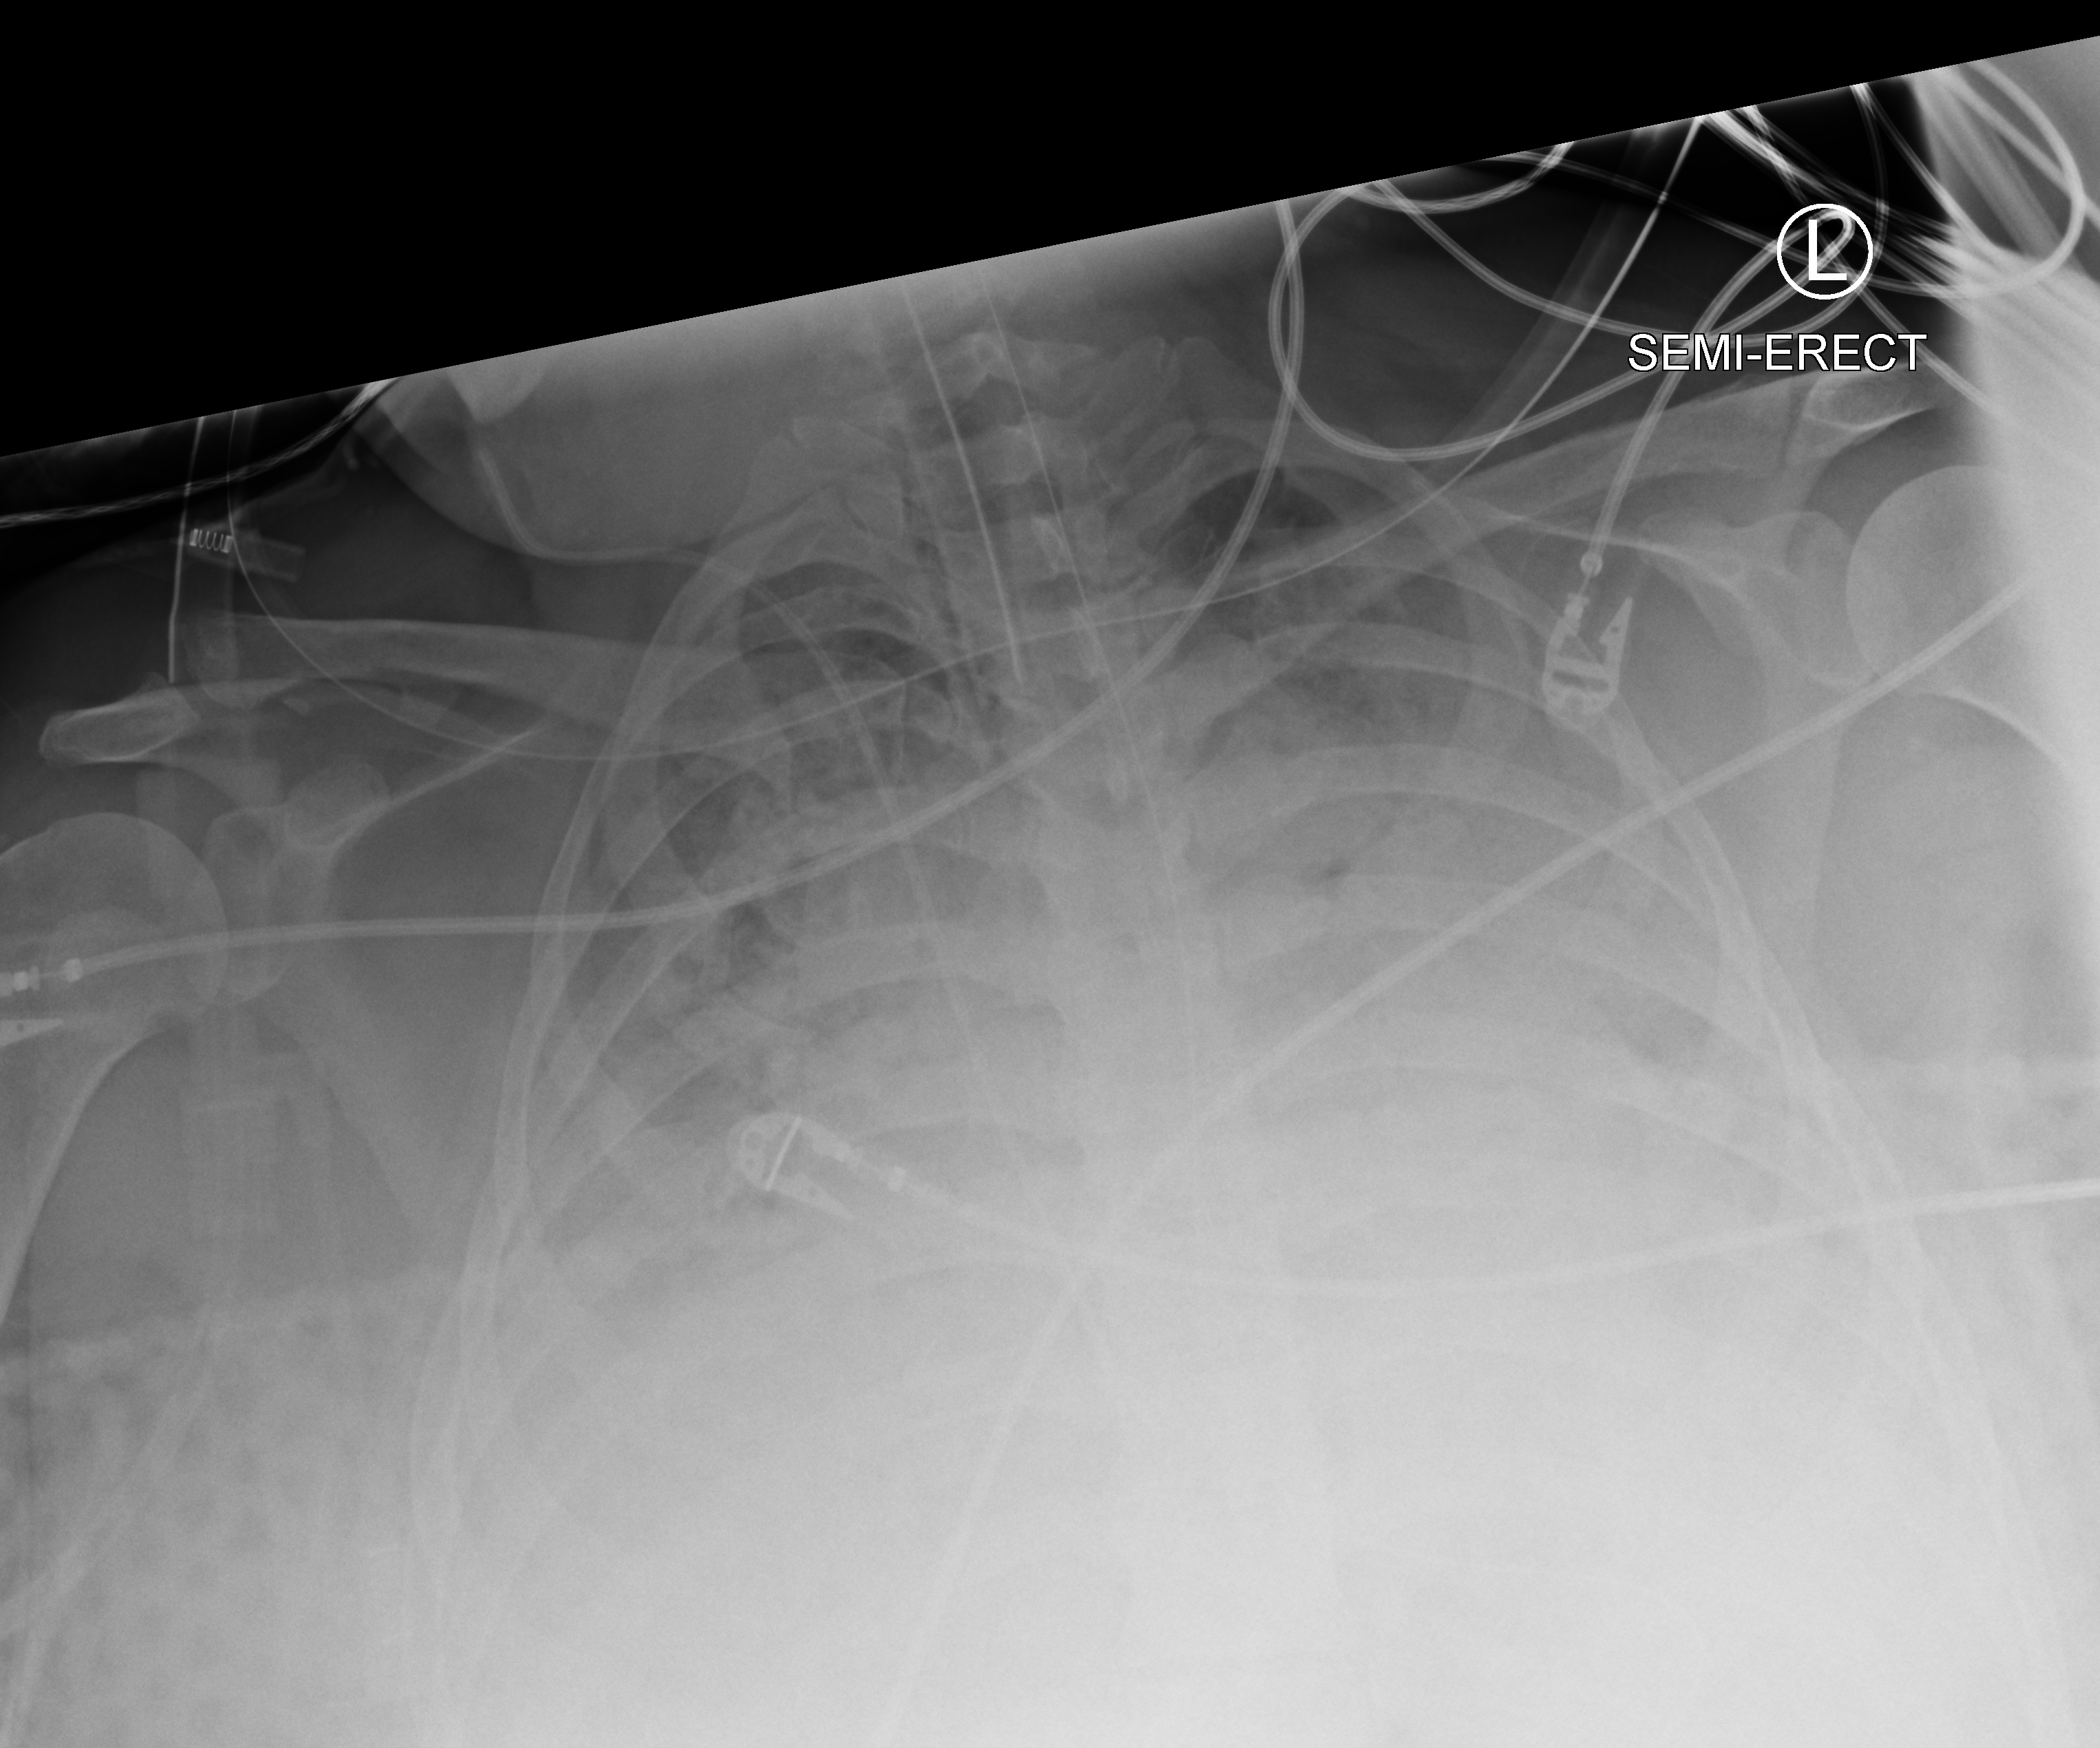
Frontal chest film.
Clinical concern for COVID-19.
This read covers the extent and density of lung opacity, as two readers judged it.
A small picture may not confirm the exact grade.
Right lung: the densest grade of opacity (grade 4, white-out), involving over 75%. Left lung: the densest grade of opacity (grade 4, white-out), involving over 75%.